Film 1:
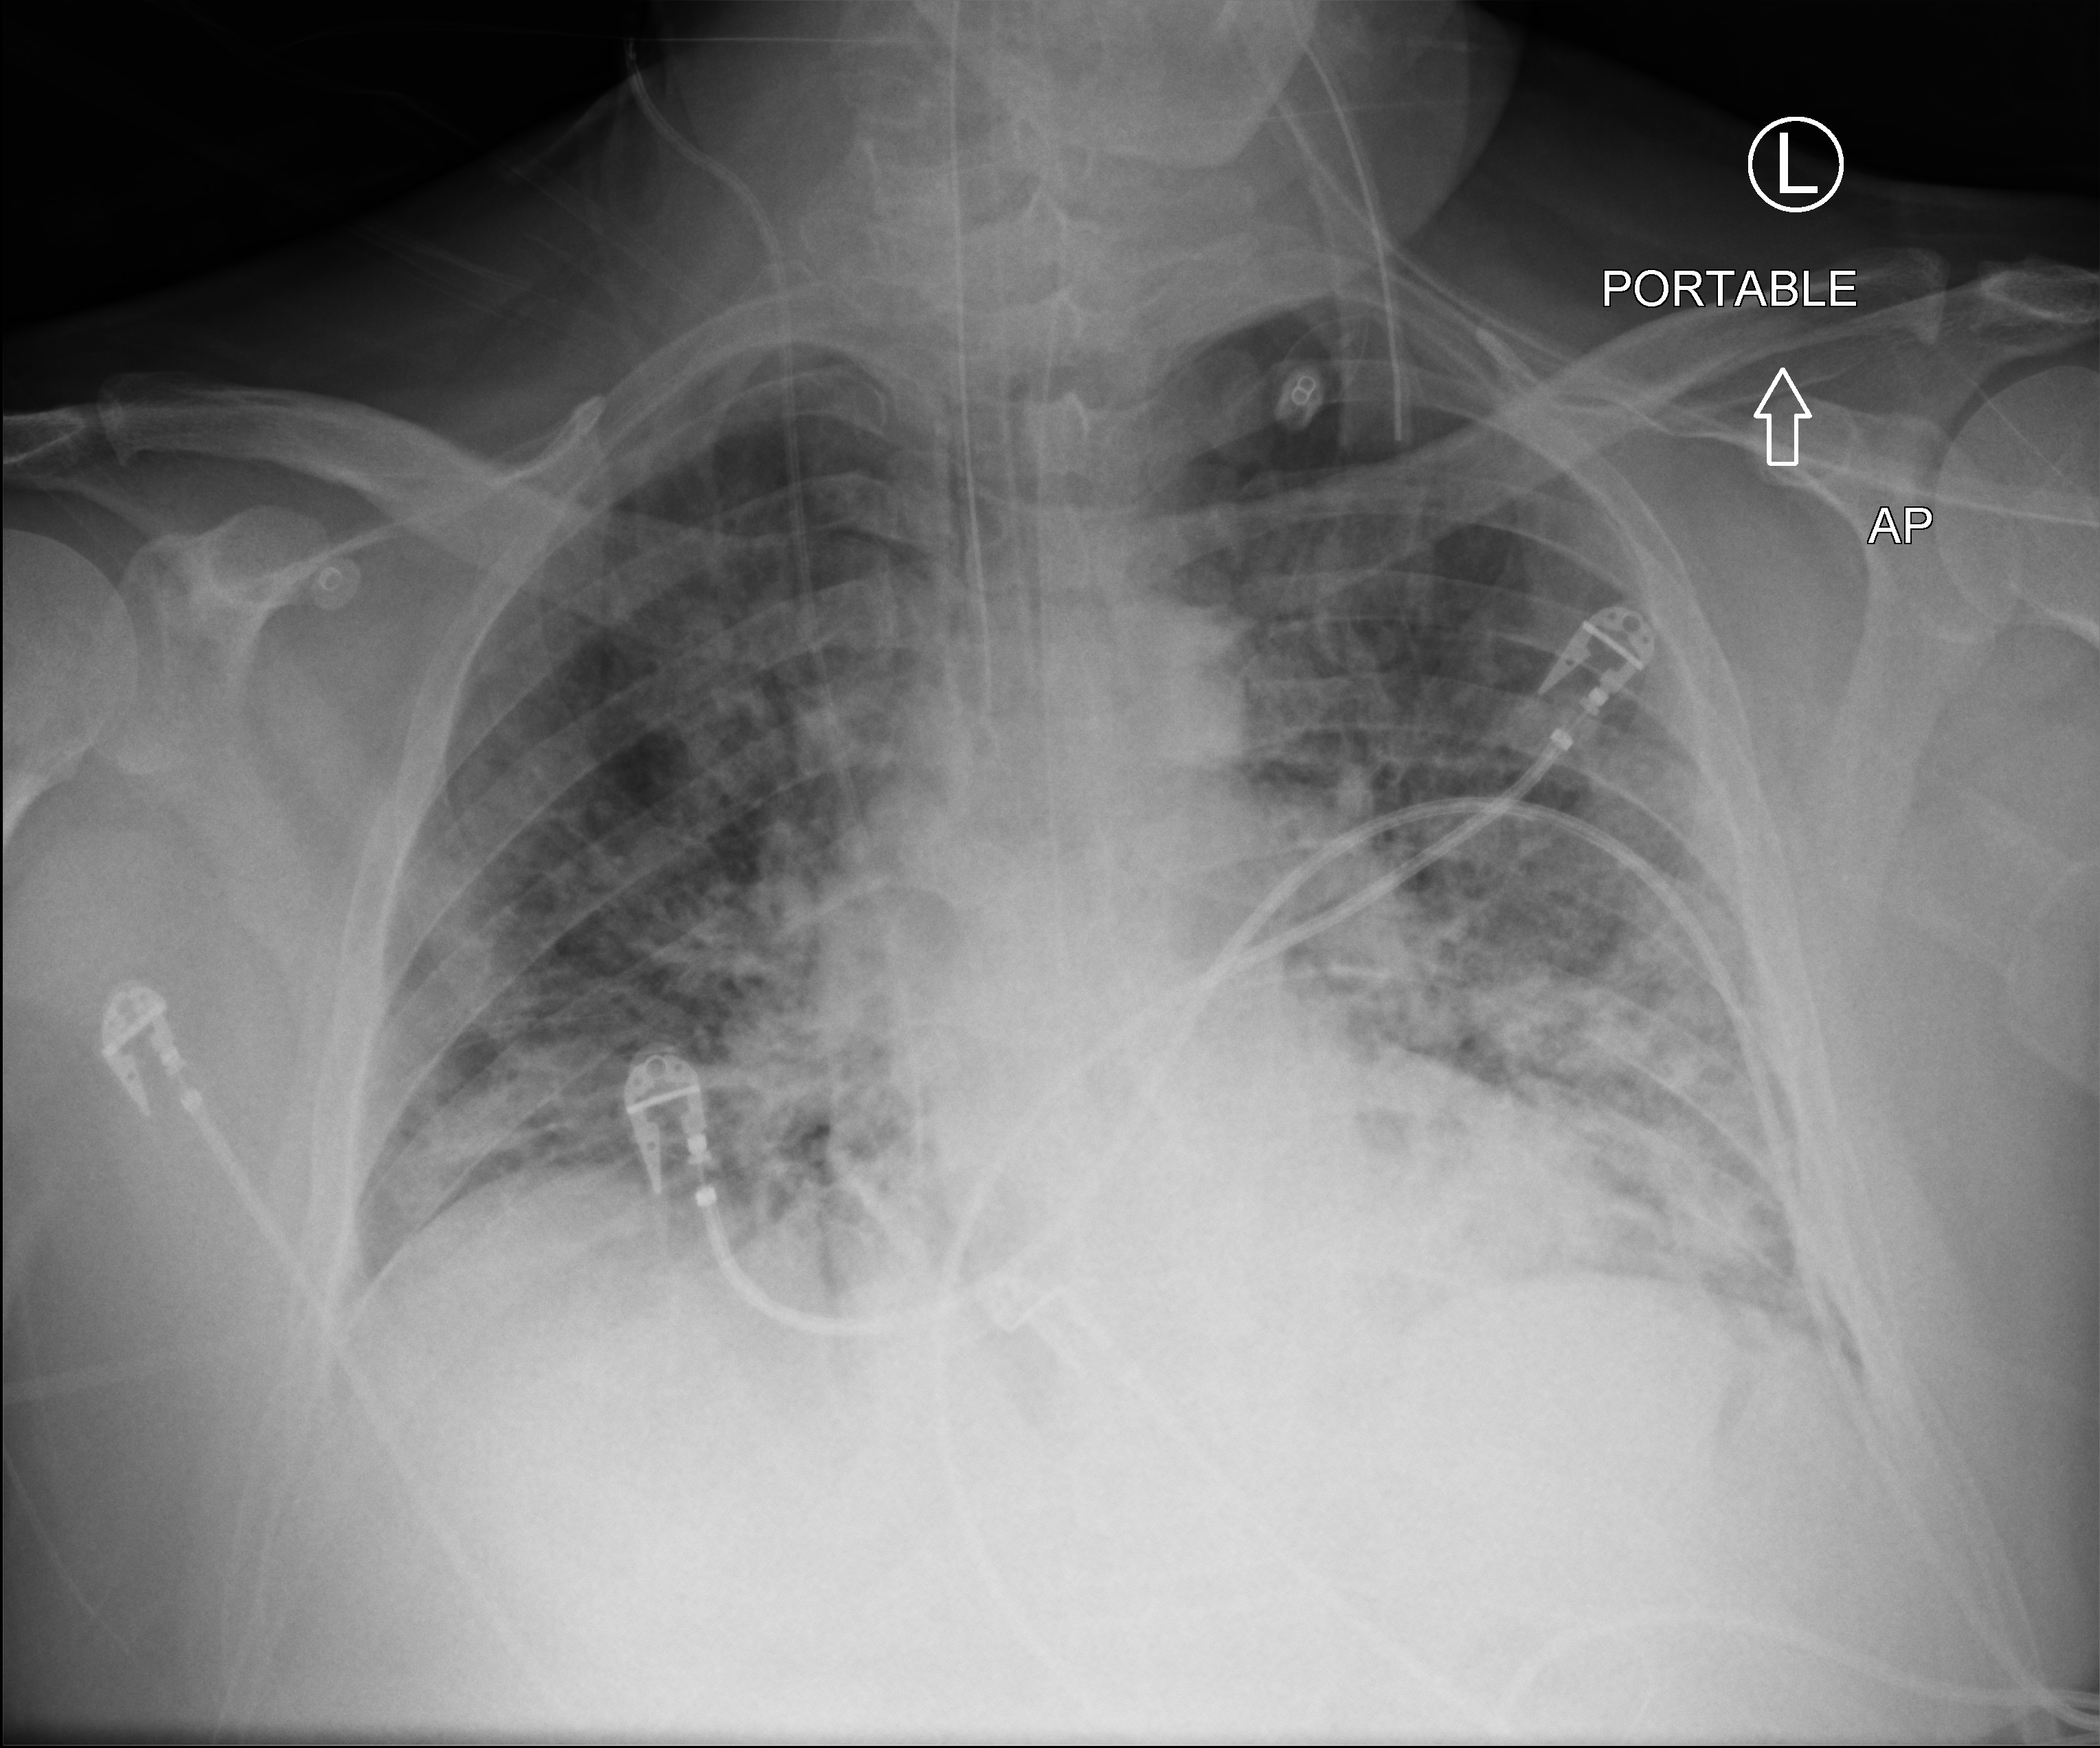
Frontal chest film.
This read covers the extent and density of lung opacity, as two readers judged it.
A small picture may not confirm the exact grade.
Right lung: ground-glass opacity, involving 25–75% (readers differ). Left lung: mixed opacity, mostly consolidation, involving 25–50%.
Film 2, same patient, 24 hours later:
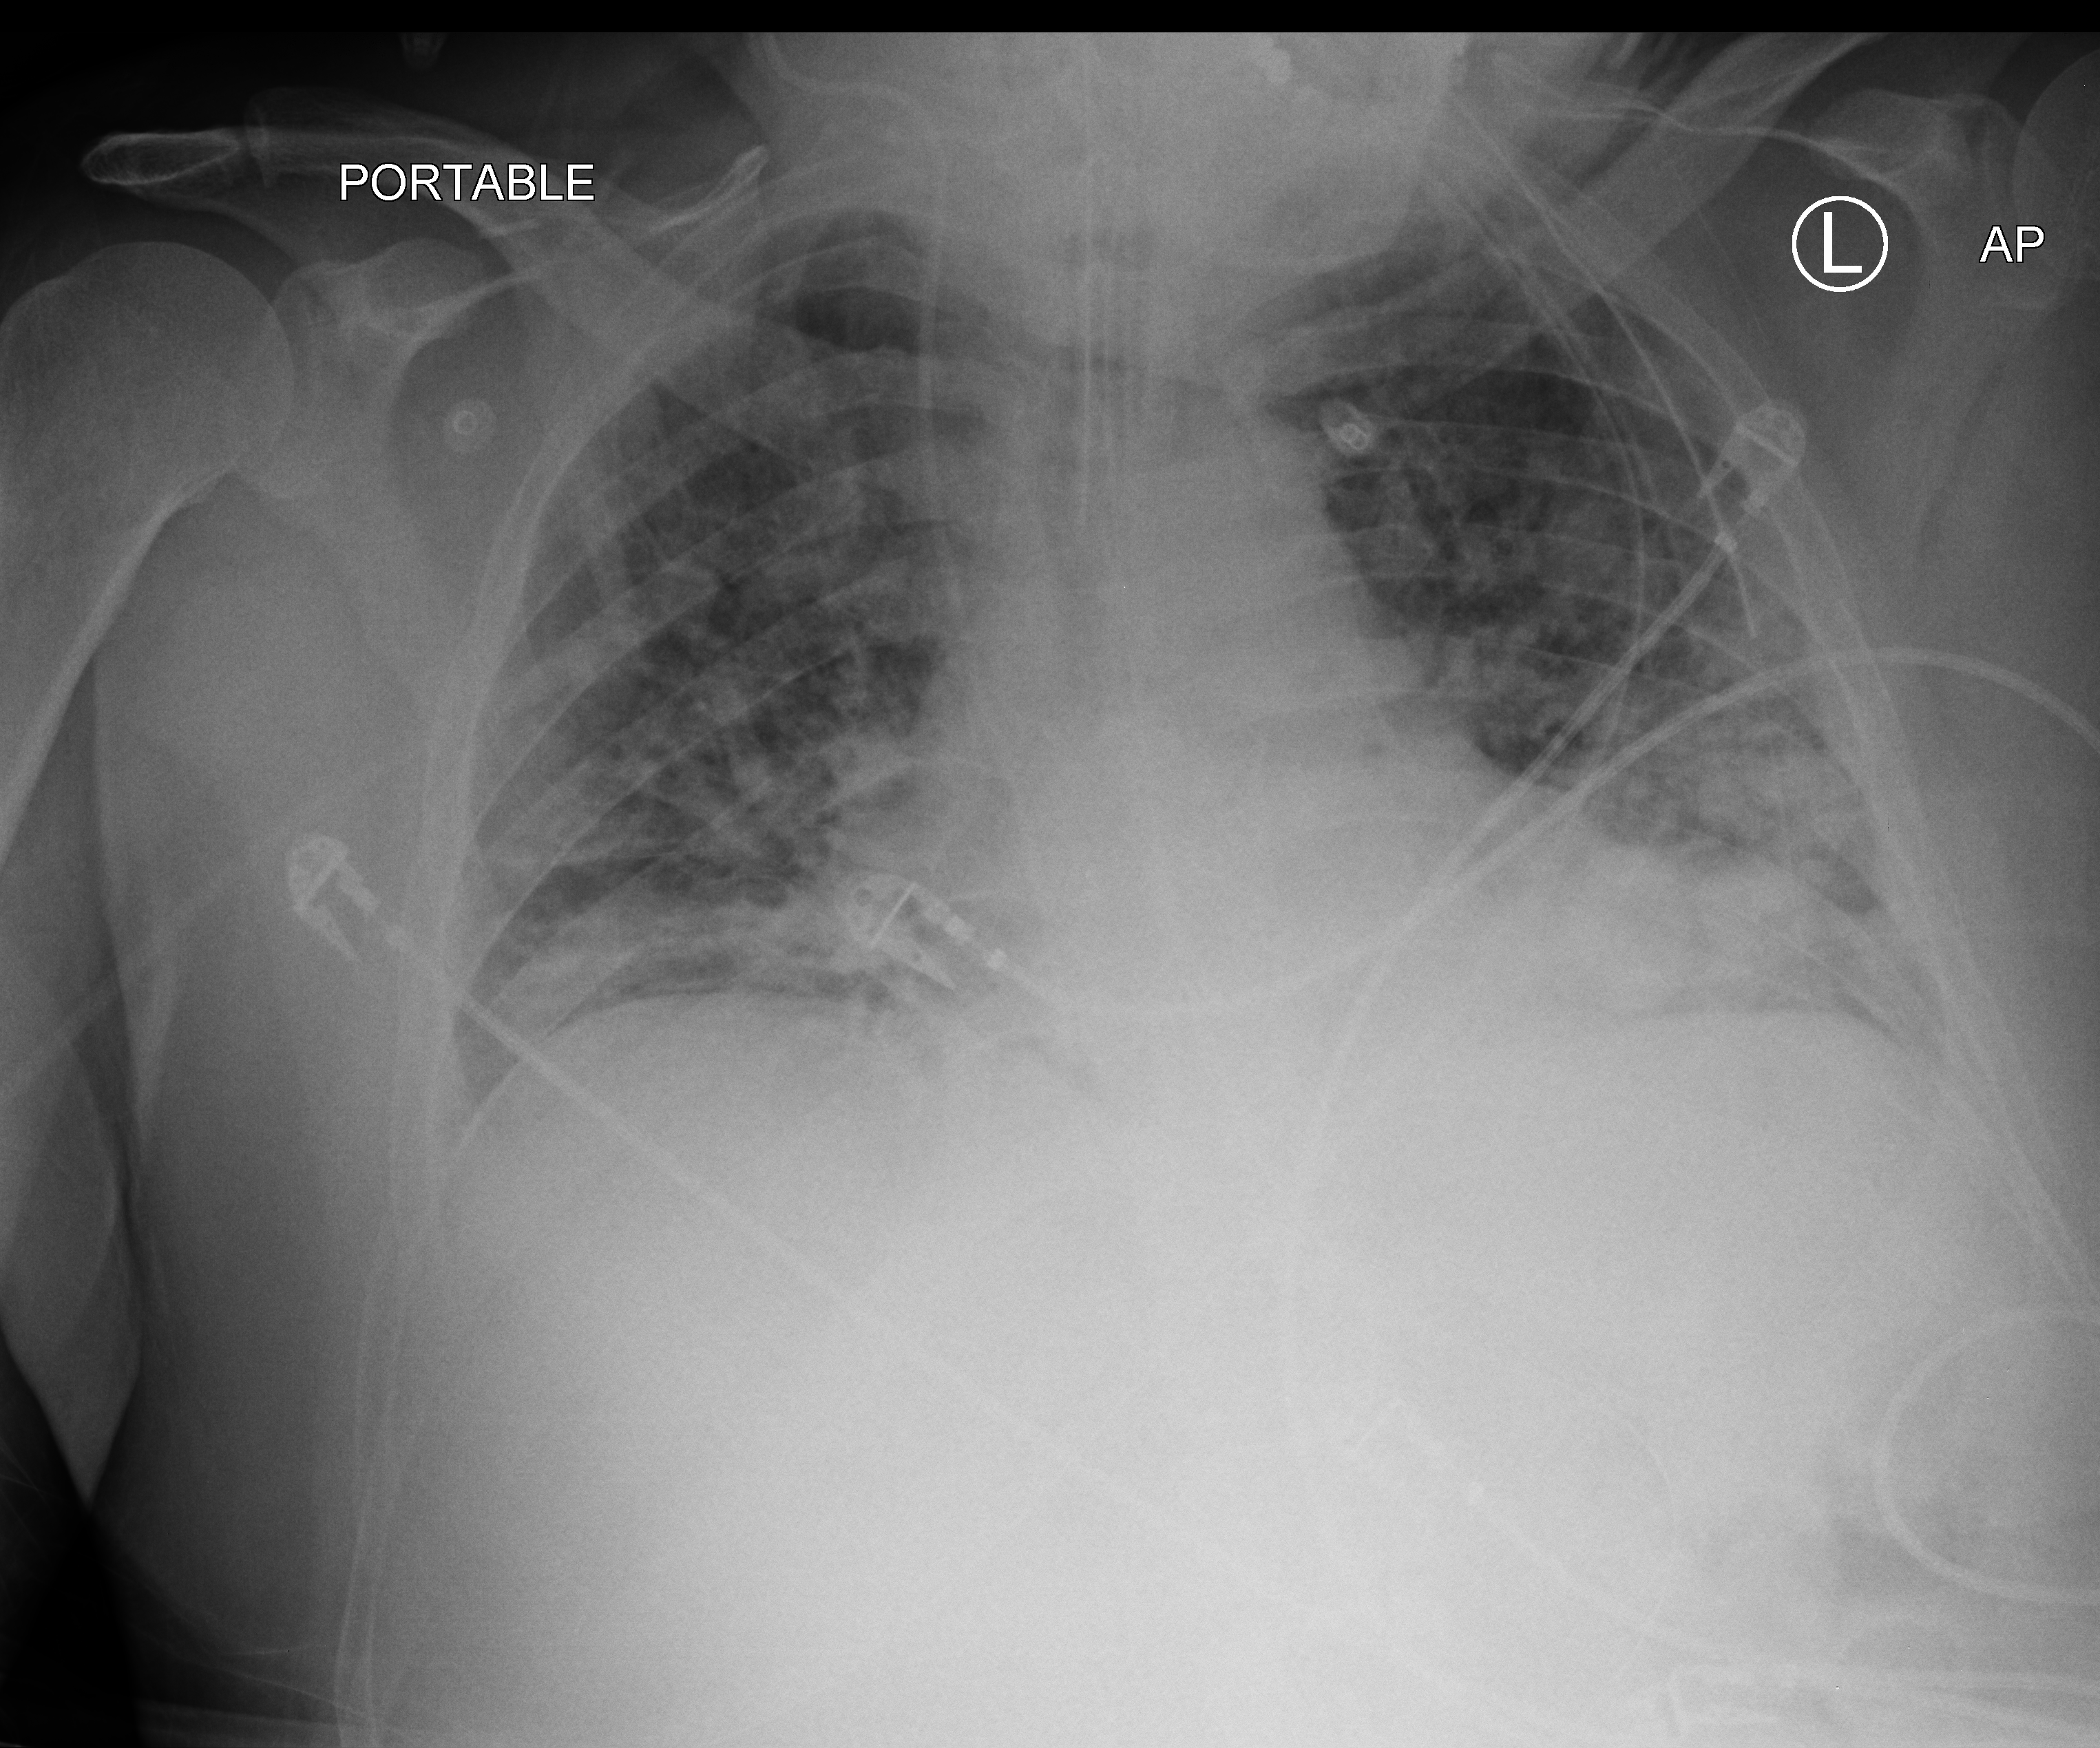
Right lung: ground-glass opacity, involving 25–75% (readers differ). Left lung: mixed opacity, mostly consolidation, involving 25–75% (readers differ).
Mean total extent rose from 4.5 of 8 on the first film to 5 on the last.